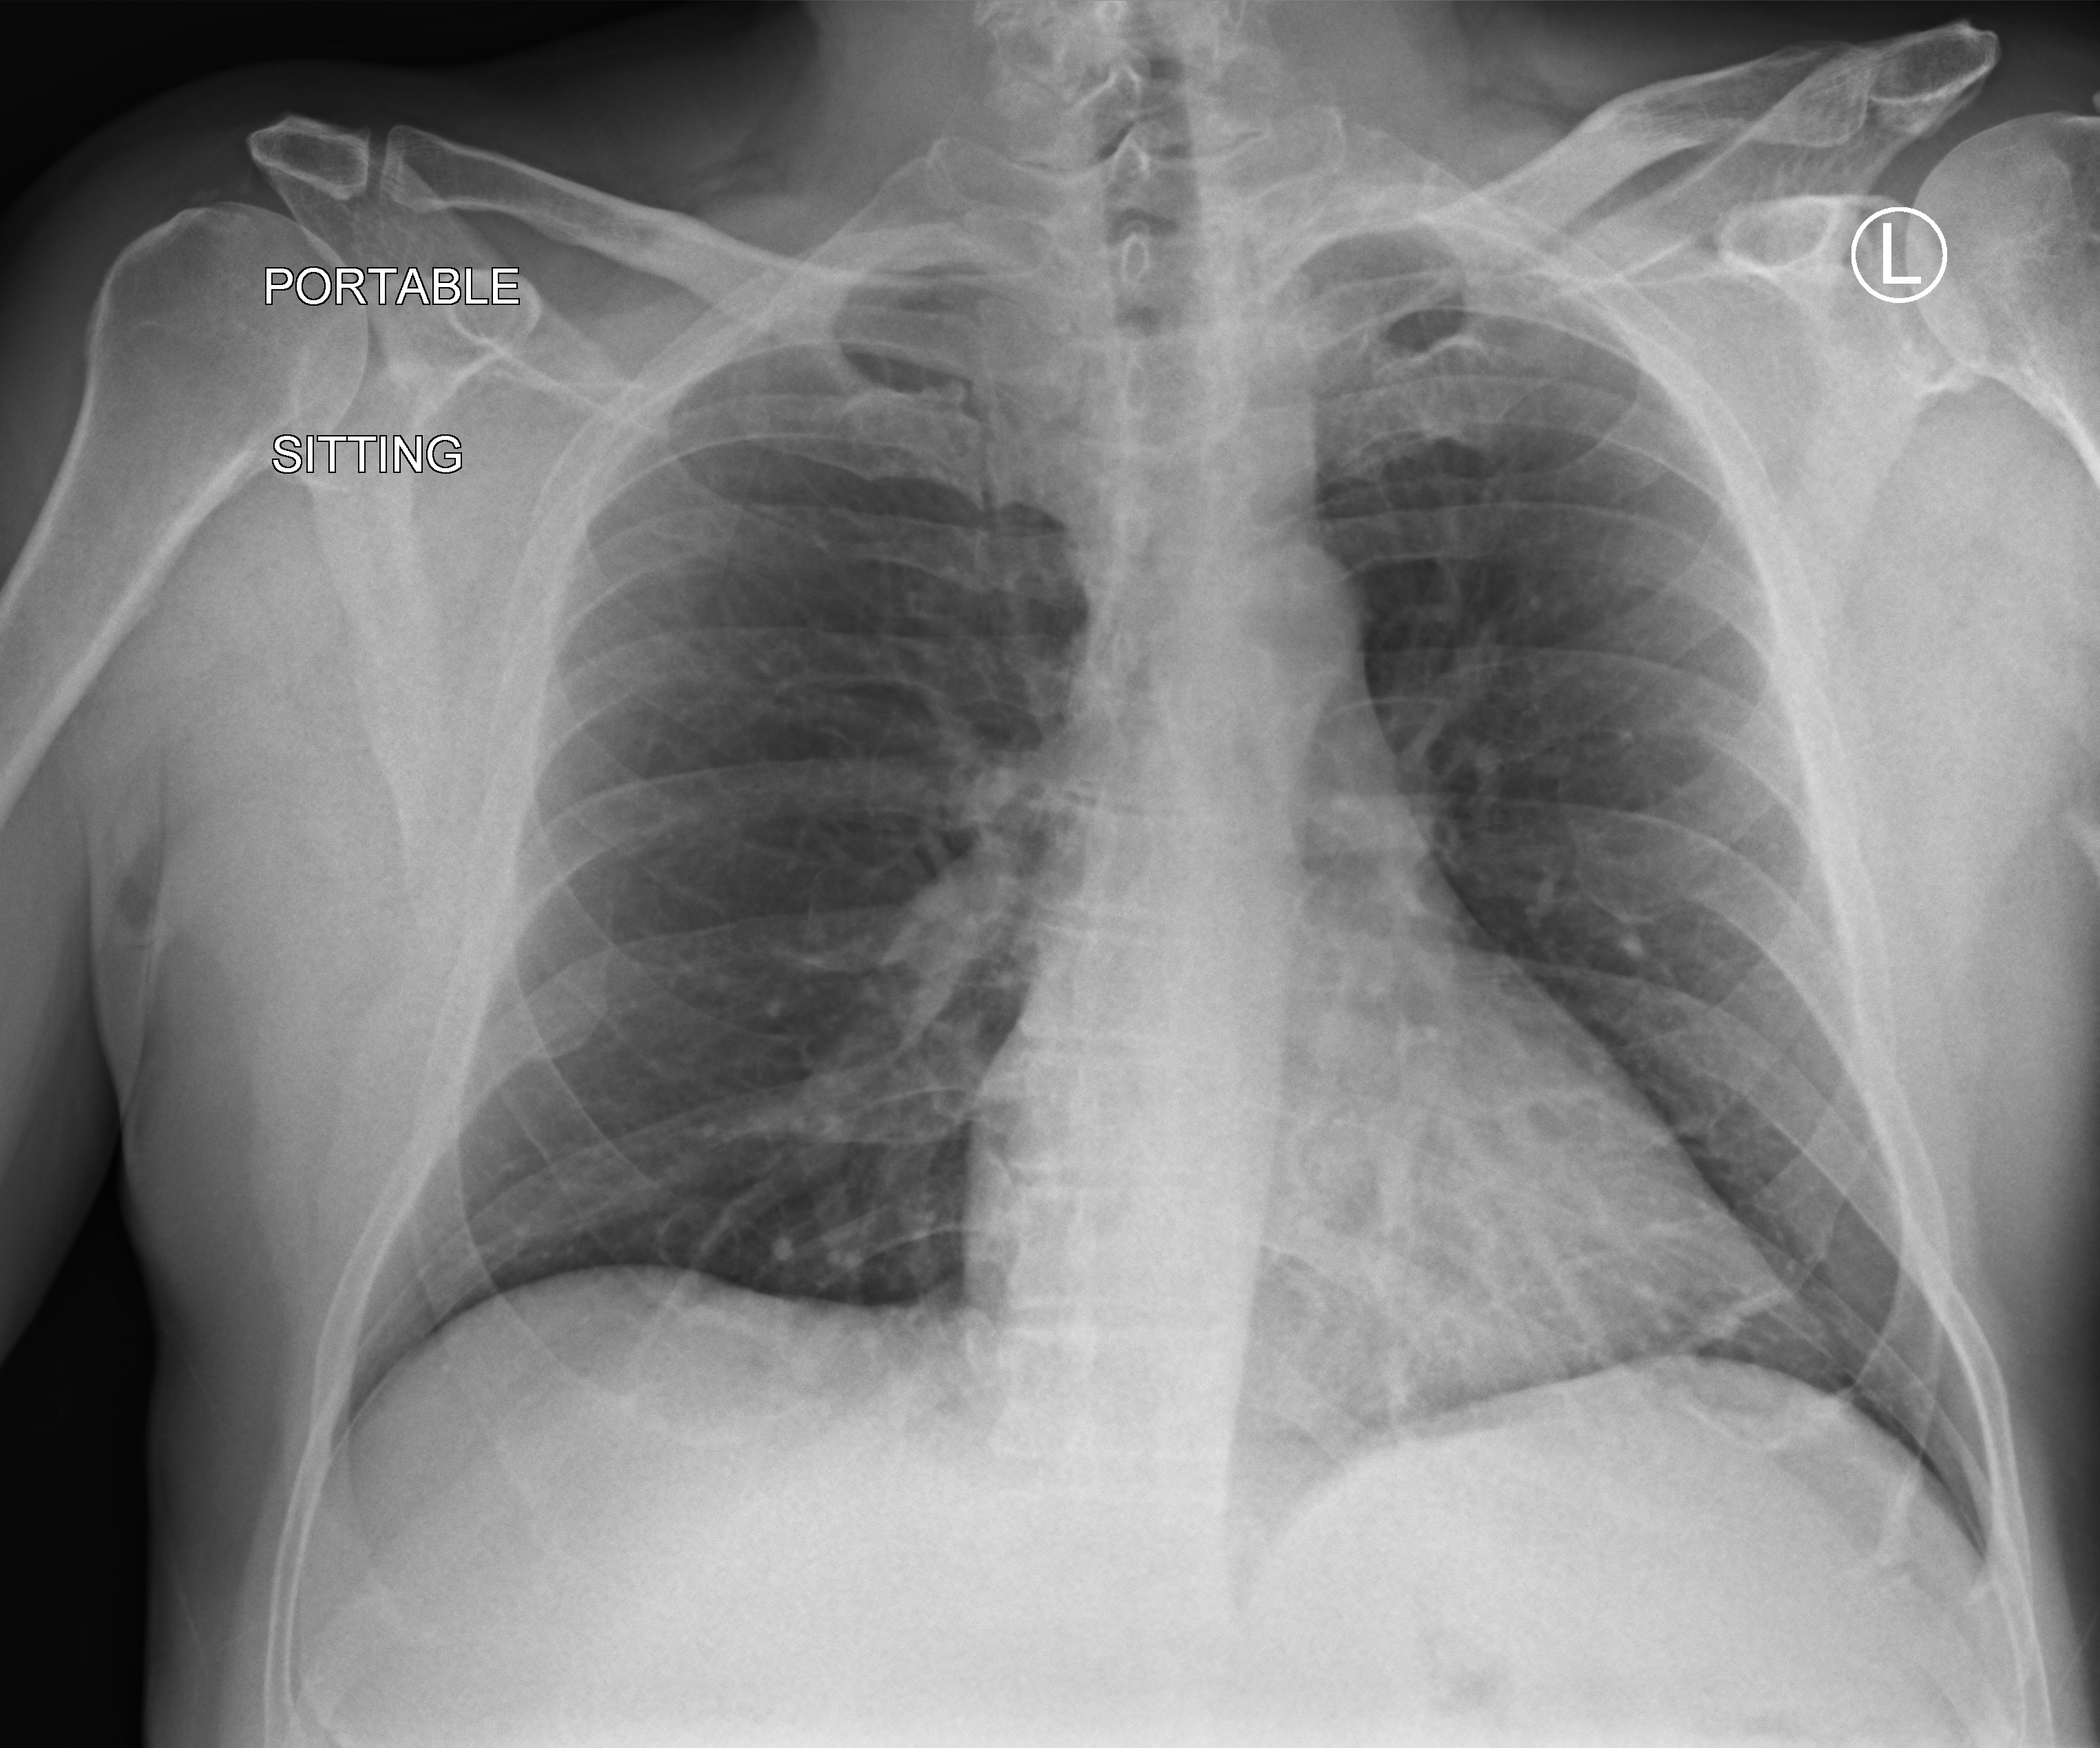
Chest X-ray, frontal view.
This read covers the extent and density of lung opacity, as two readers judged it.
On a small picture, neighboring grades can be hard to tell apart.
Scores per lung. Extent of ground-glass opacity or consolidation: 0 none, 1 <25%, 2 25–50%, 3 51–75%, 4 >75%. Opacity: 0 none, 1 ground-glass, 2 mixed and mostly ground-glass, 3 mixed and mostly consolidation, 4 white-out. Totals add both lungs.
Reader 1: extent right 0, left 0 (total 0); opacity right 0, left 0 (total 0).
Reader 2: extent right 0, left 0 (total 0); opacity right 0, left 0 (total 0).